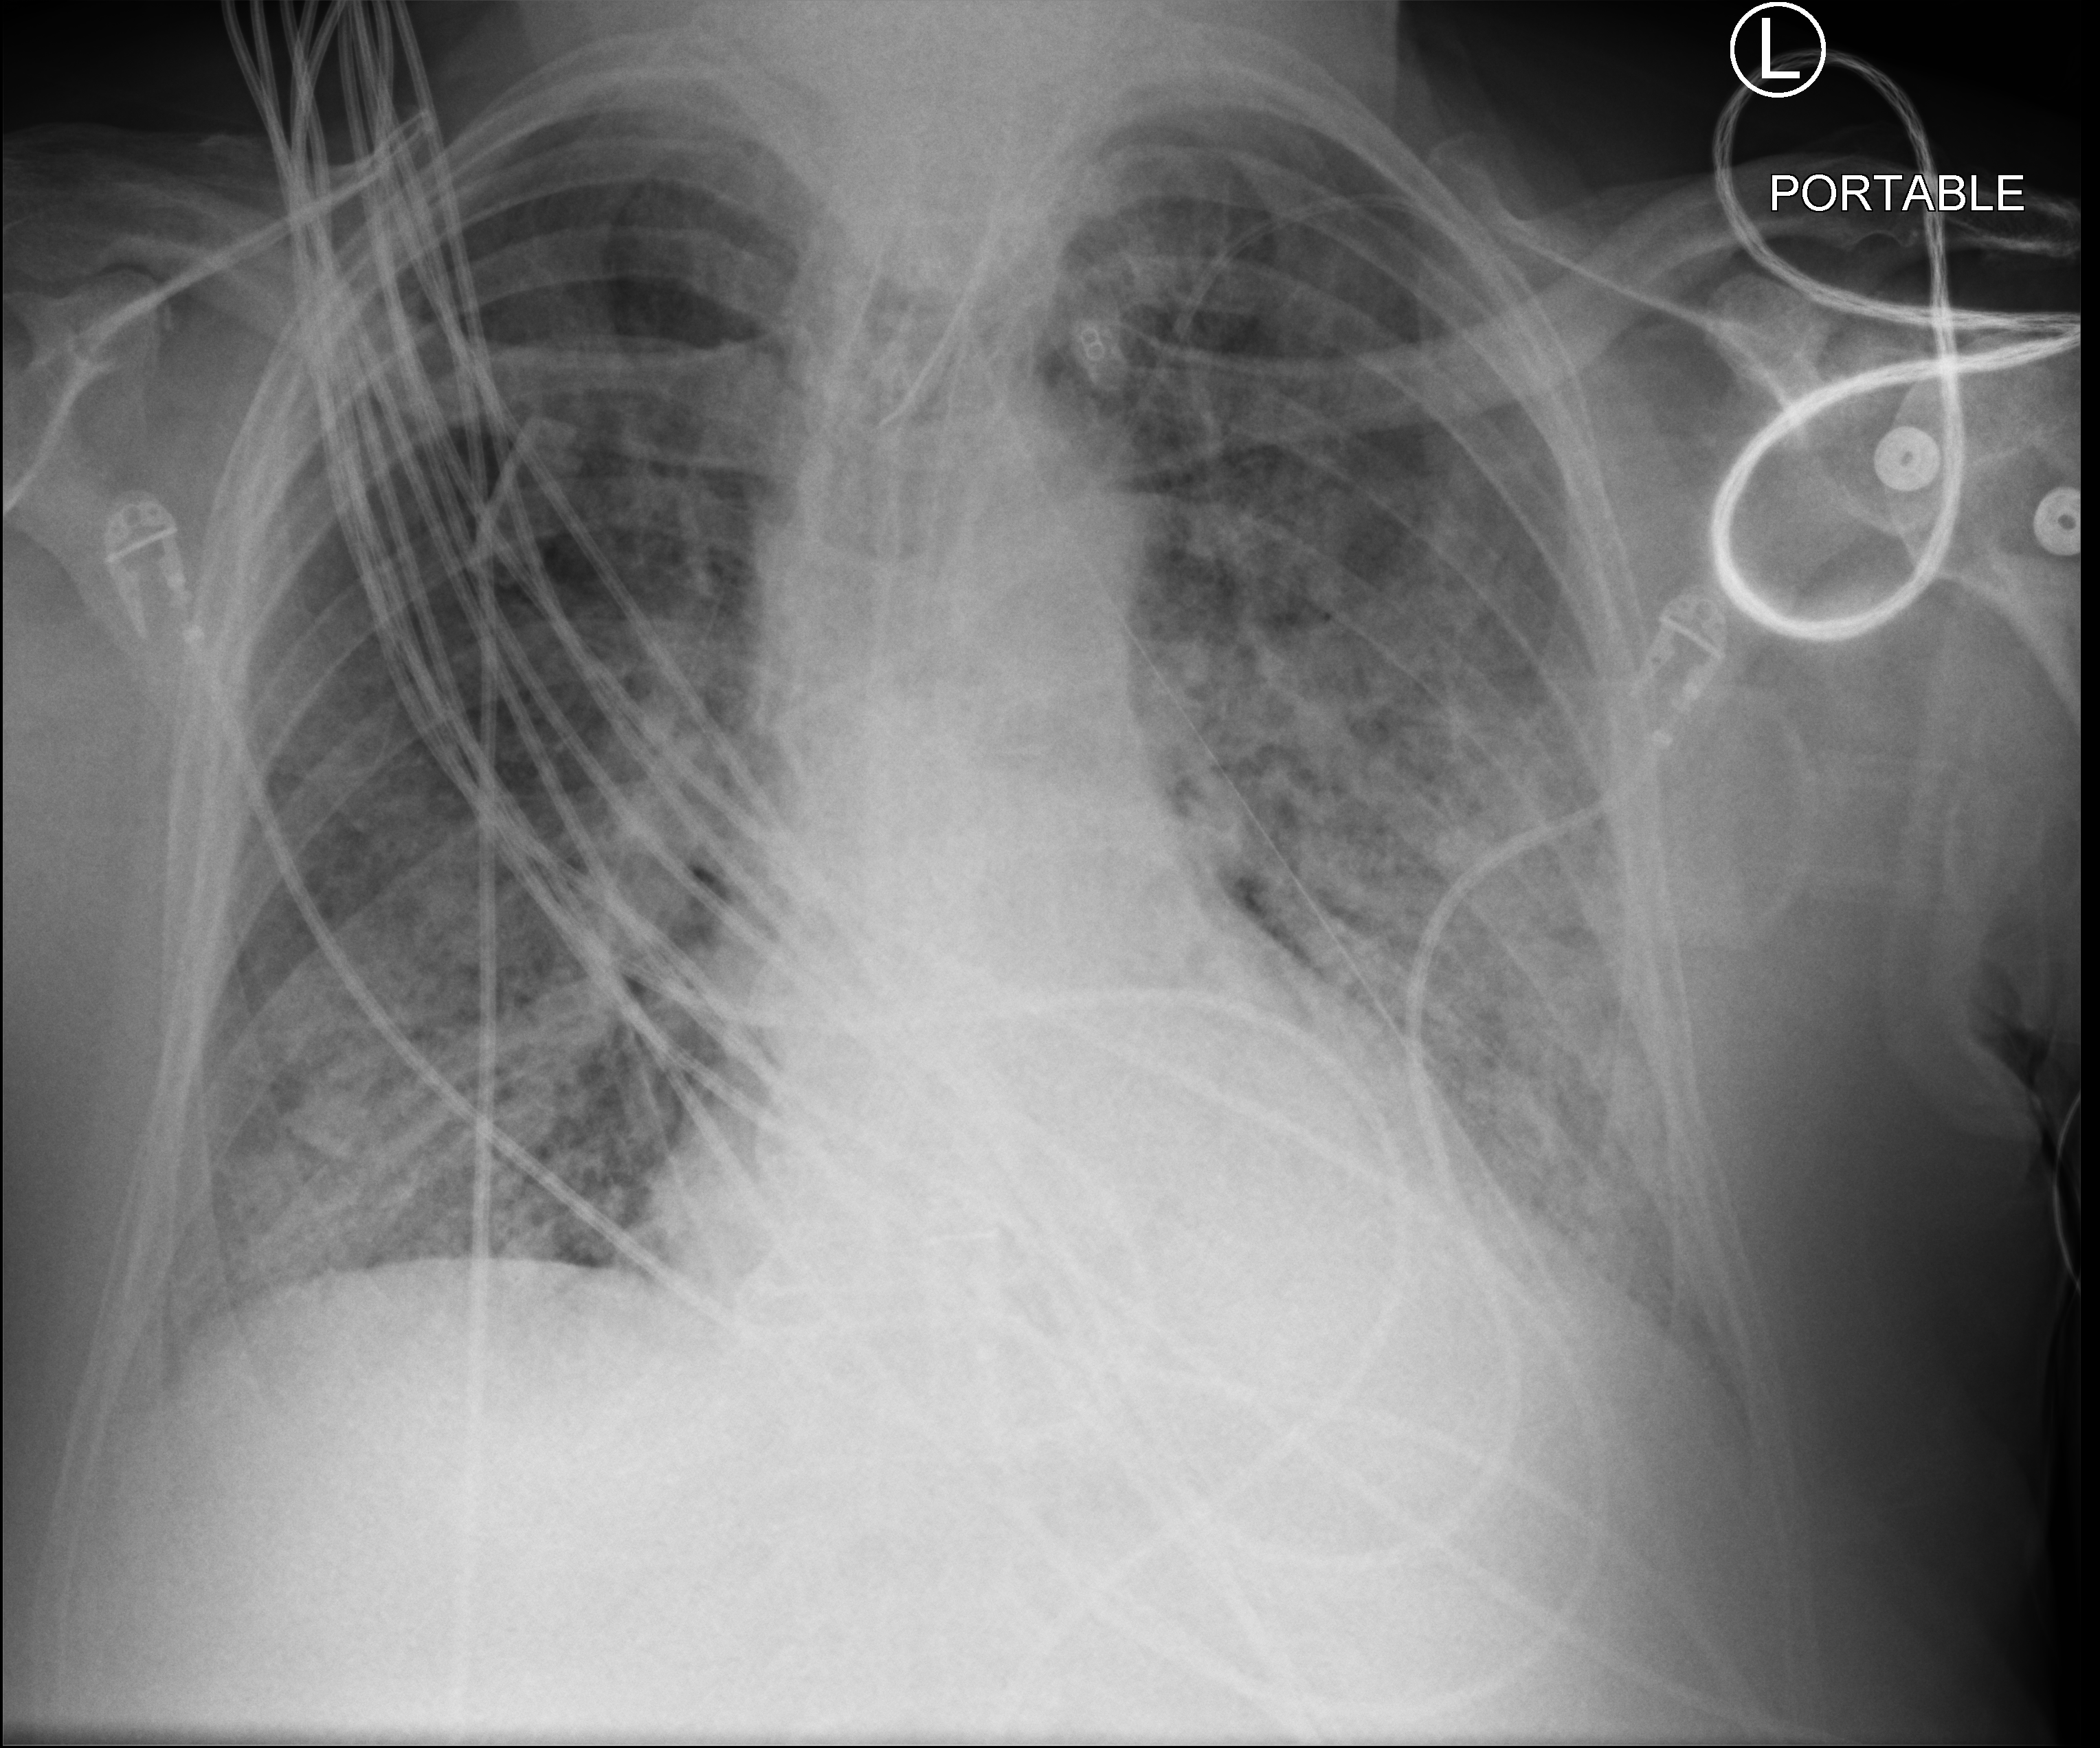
Frontal chest film.
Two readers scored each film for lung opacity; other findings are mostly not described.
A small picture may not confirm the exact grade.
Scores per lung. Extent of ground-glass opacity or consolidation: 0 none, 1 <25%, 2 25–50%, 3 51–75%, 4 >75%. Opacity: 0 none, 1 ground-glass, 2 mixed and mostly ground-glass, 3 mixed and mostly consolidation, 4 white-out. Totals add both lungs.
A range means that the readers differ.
Right lung extent 1–2, opacity 1; left lung extent 3, opacity 1–2. Mean totals: extent 4.5 of 8, opacity 2.5 of 8.